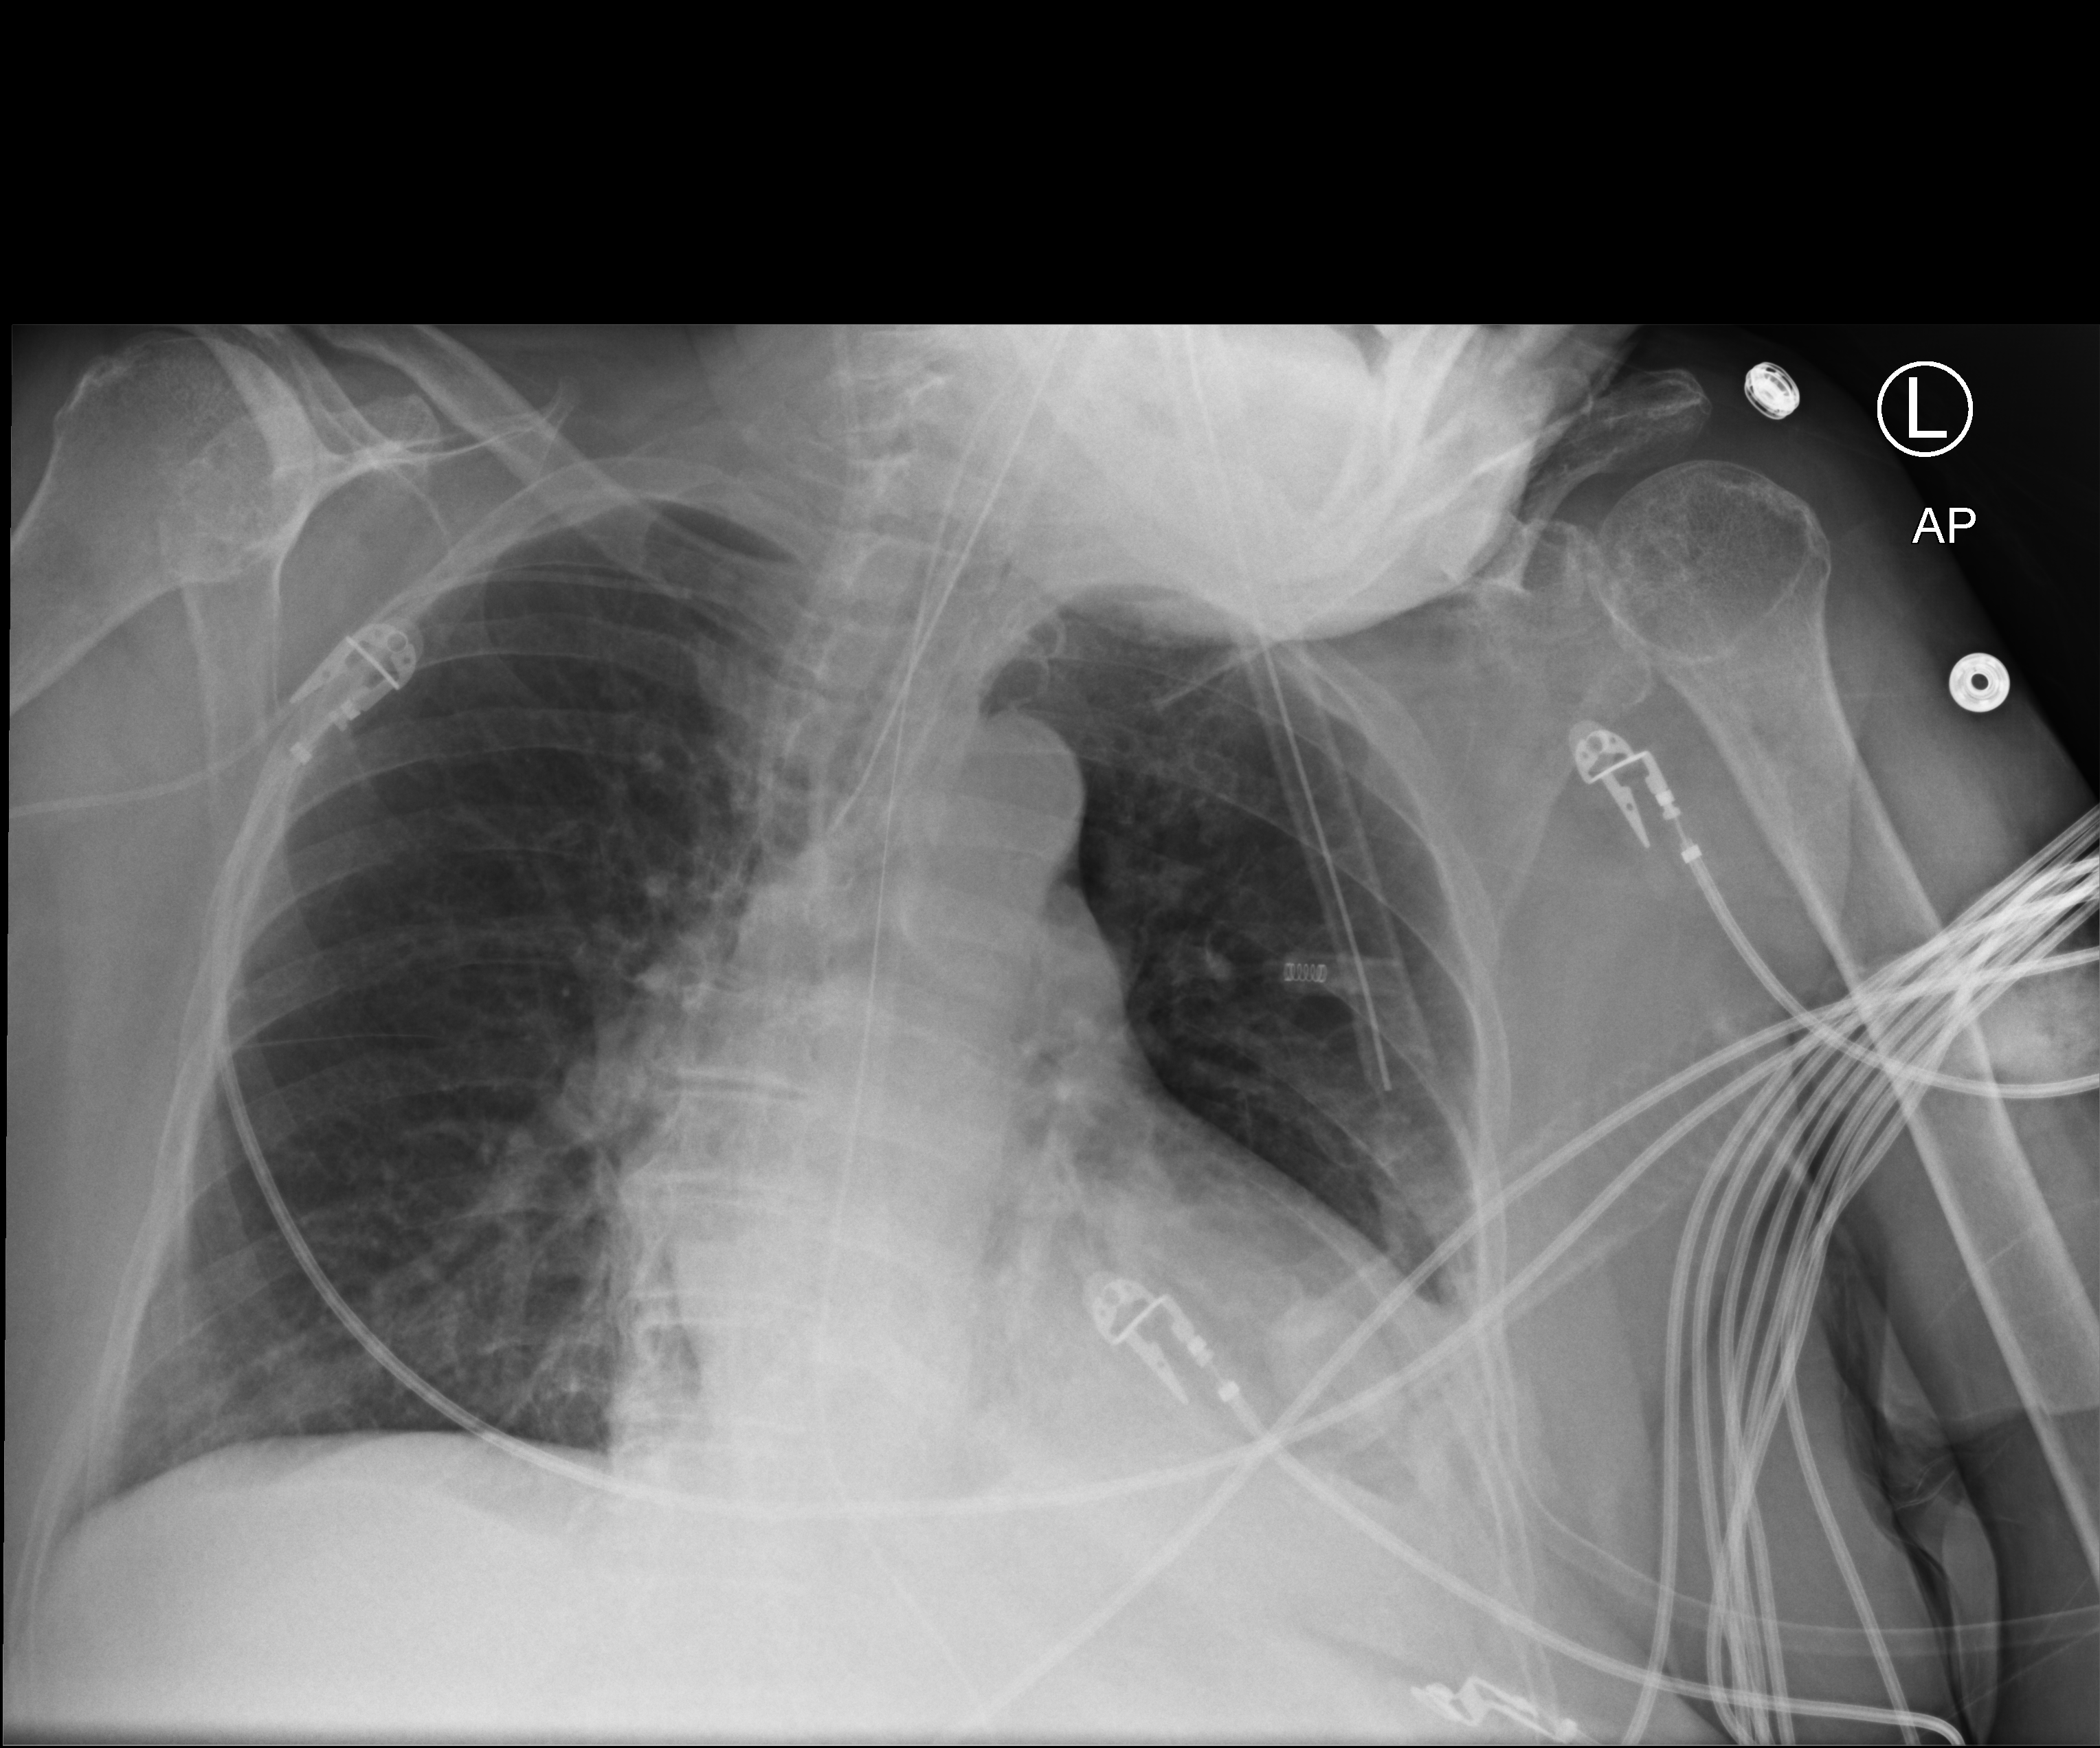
Chest X-ray, frontal view.
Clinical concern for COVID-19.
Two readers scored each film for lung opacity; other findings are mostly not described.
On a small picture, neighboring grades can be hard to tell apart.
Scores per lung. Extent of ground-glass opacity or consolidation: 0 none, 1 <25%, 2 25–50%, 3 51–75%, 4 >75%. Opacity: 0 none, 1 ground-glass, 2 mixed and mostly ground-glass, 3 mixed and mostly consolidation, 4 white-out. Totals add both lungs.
Reader 1: extent right 1, left 1 (total 2); opacity right 1, left 3 (total 4).
Reader 2: extent right 0, left 1 (total 1); opacity right 0, left 2 (total 2).